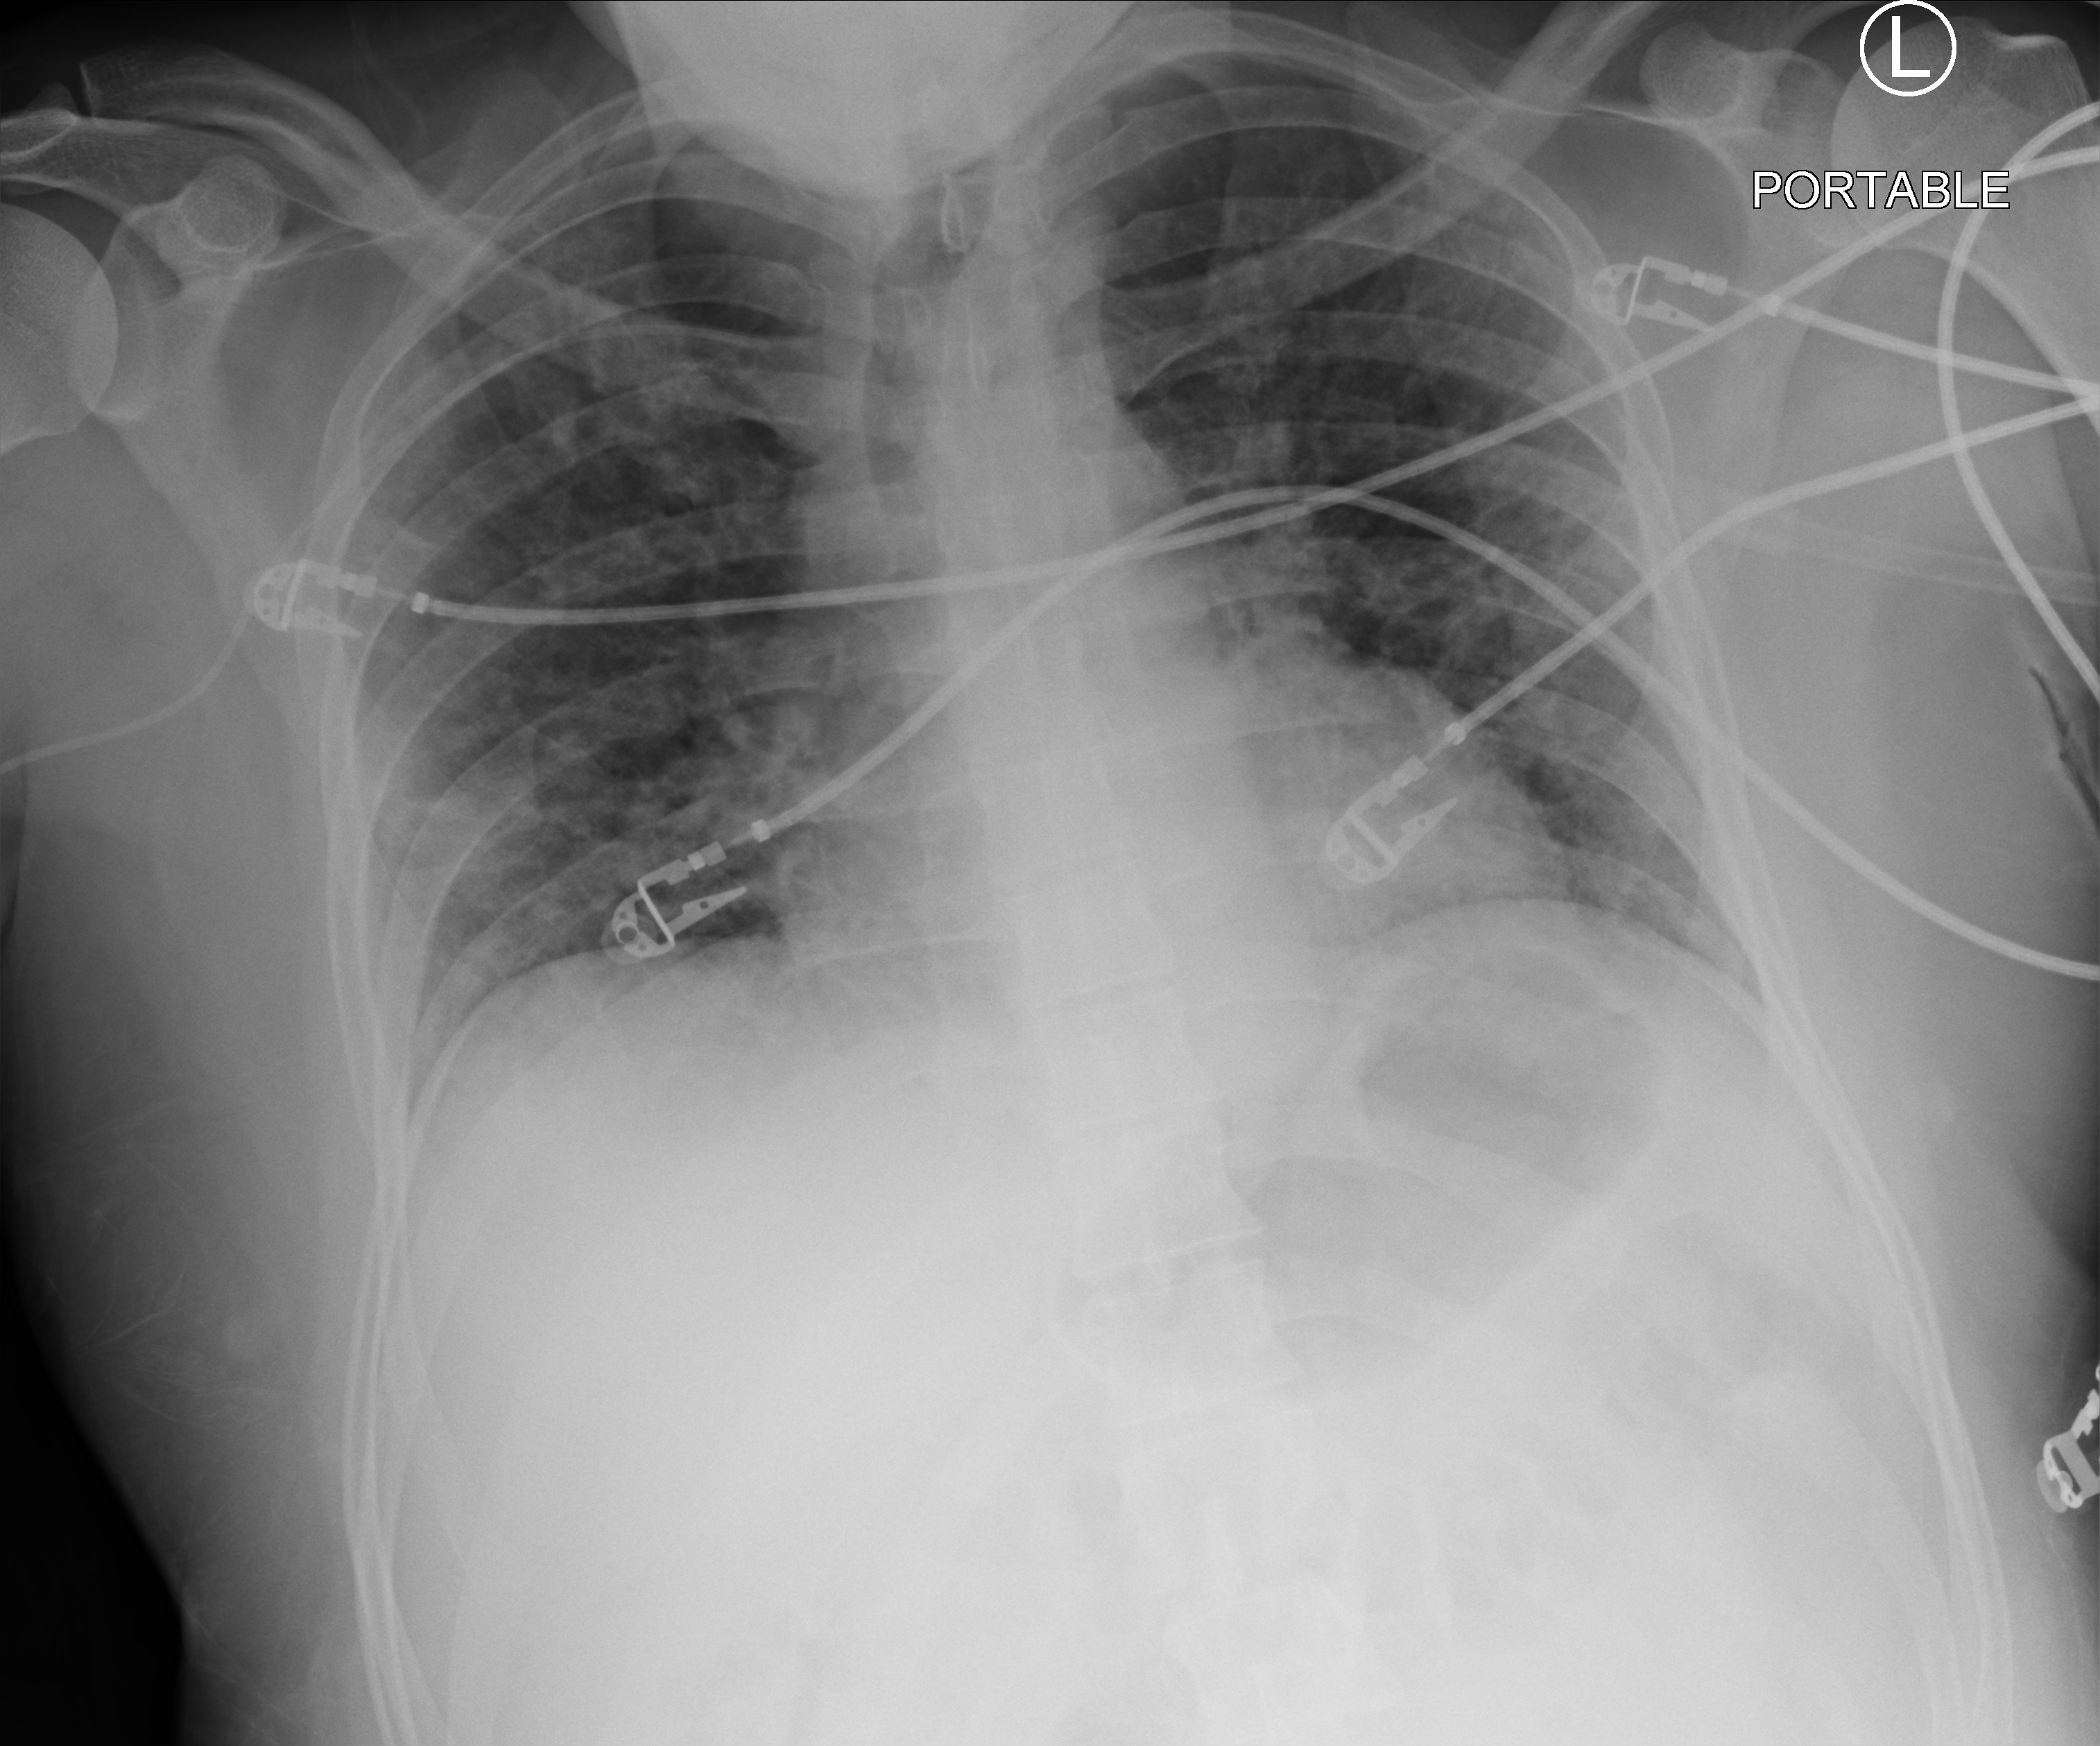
Frontal chest film.
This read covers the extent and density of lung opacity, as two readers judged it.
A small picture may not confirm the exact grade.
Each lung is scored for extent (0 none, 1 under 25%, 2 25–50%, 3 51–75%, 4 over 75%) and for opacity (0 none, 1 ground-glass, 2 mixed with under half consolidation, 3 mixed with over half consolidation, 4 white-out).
{"reads": [{"right_extent": 2, "right_opacity": 1, "left_extent": 1, "left_opacity": 1}, {"right_extent": 1, "right_opacity": 1, "left_extent": 1, "left_opacity": 1}]}